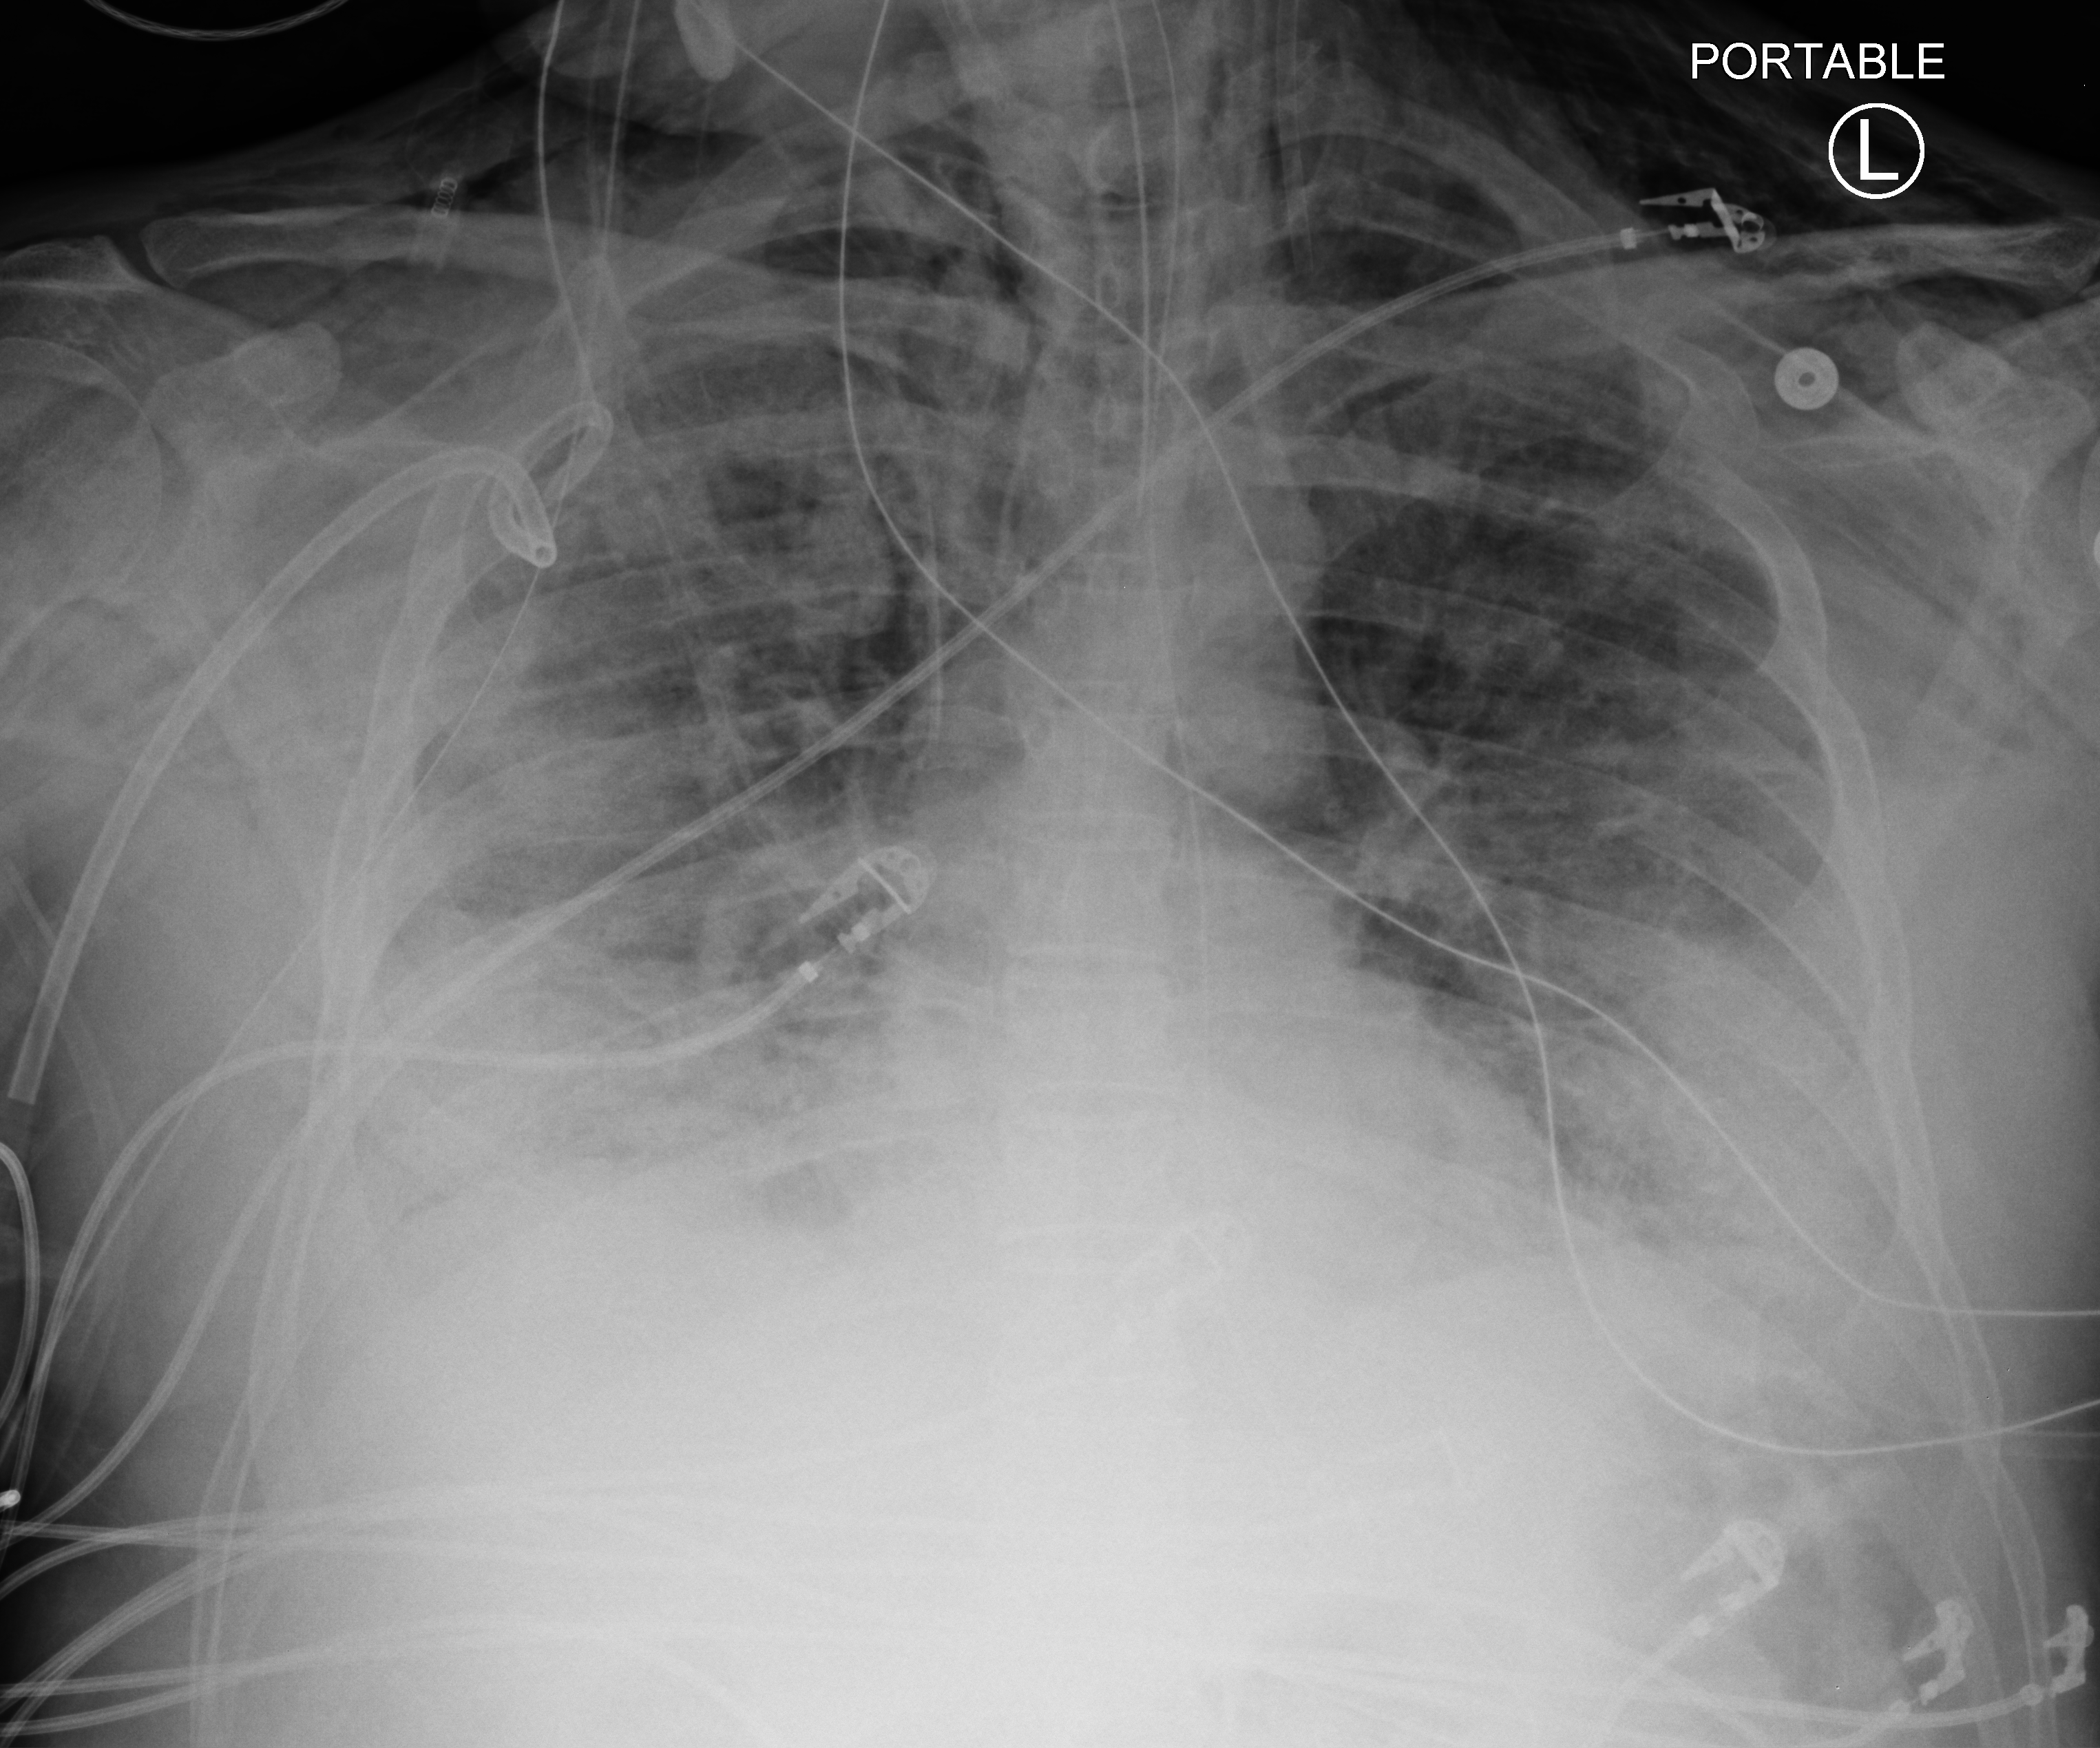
Frontal chest film.
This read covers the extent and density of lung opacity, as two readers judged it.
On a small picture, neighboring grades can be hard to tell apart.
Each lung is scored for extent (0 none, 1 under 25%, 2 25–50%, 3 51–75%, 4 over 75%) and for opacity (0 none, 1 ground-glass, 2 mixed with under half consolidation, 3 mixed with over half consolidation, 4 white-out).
{"reads": [{"right_extent": 4, "right_opacity": 3, "left_extent": 4, "left_opacity": 2}, {"right_extent": 4, "right_opacity": 3, "left_extent": 4, "left_opacity": 2}]}